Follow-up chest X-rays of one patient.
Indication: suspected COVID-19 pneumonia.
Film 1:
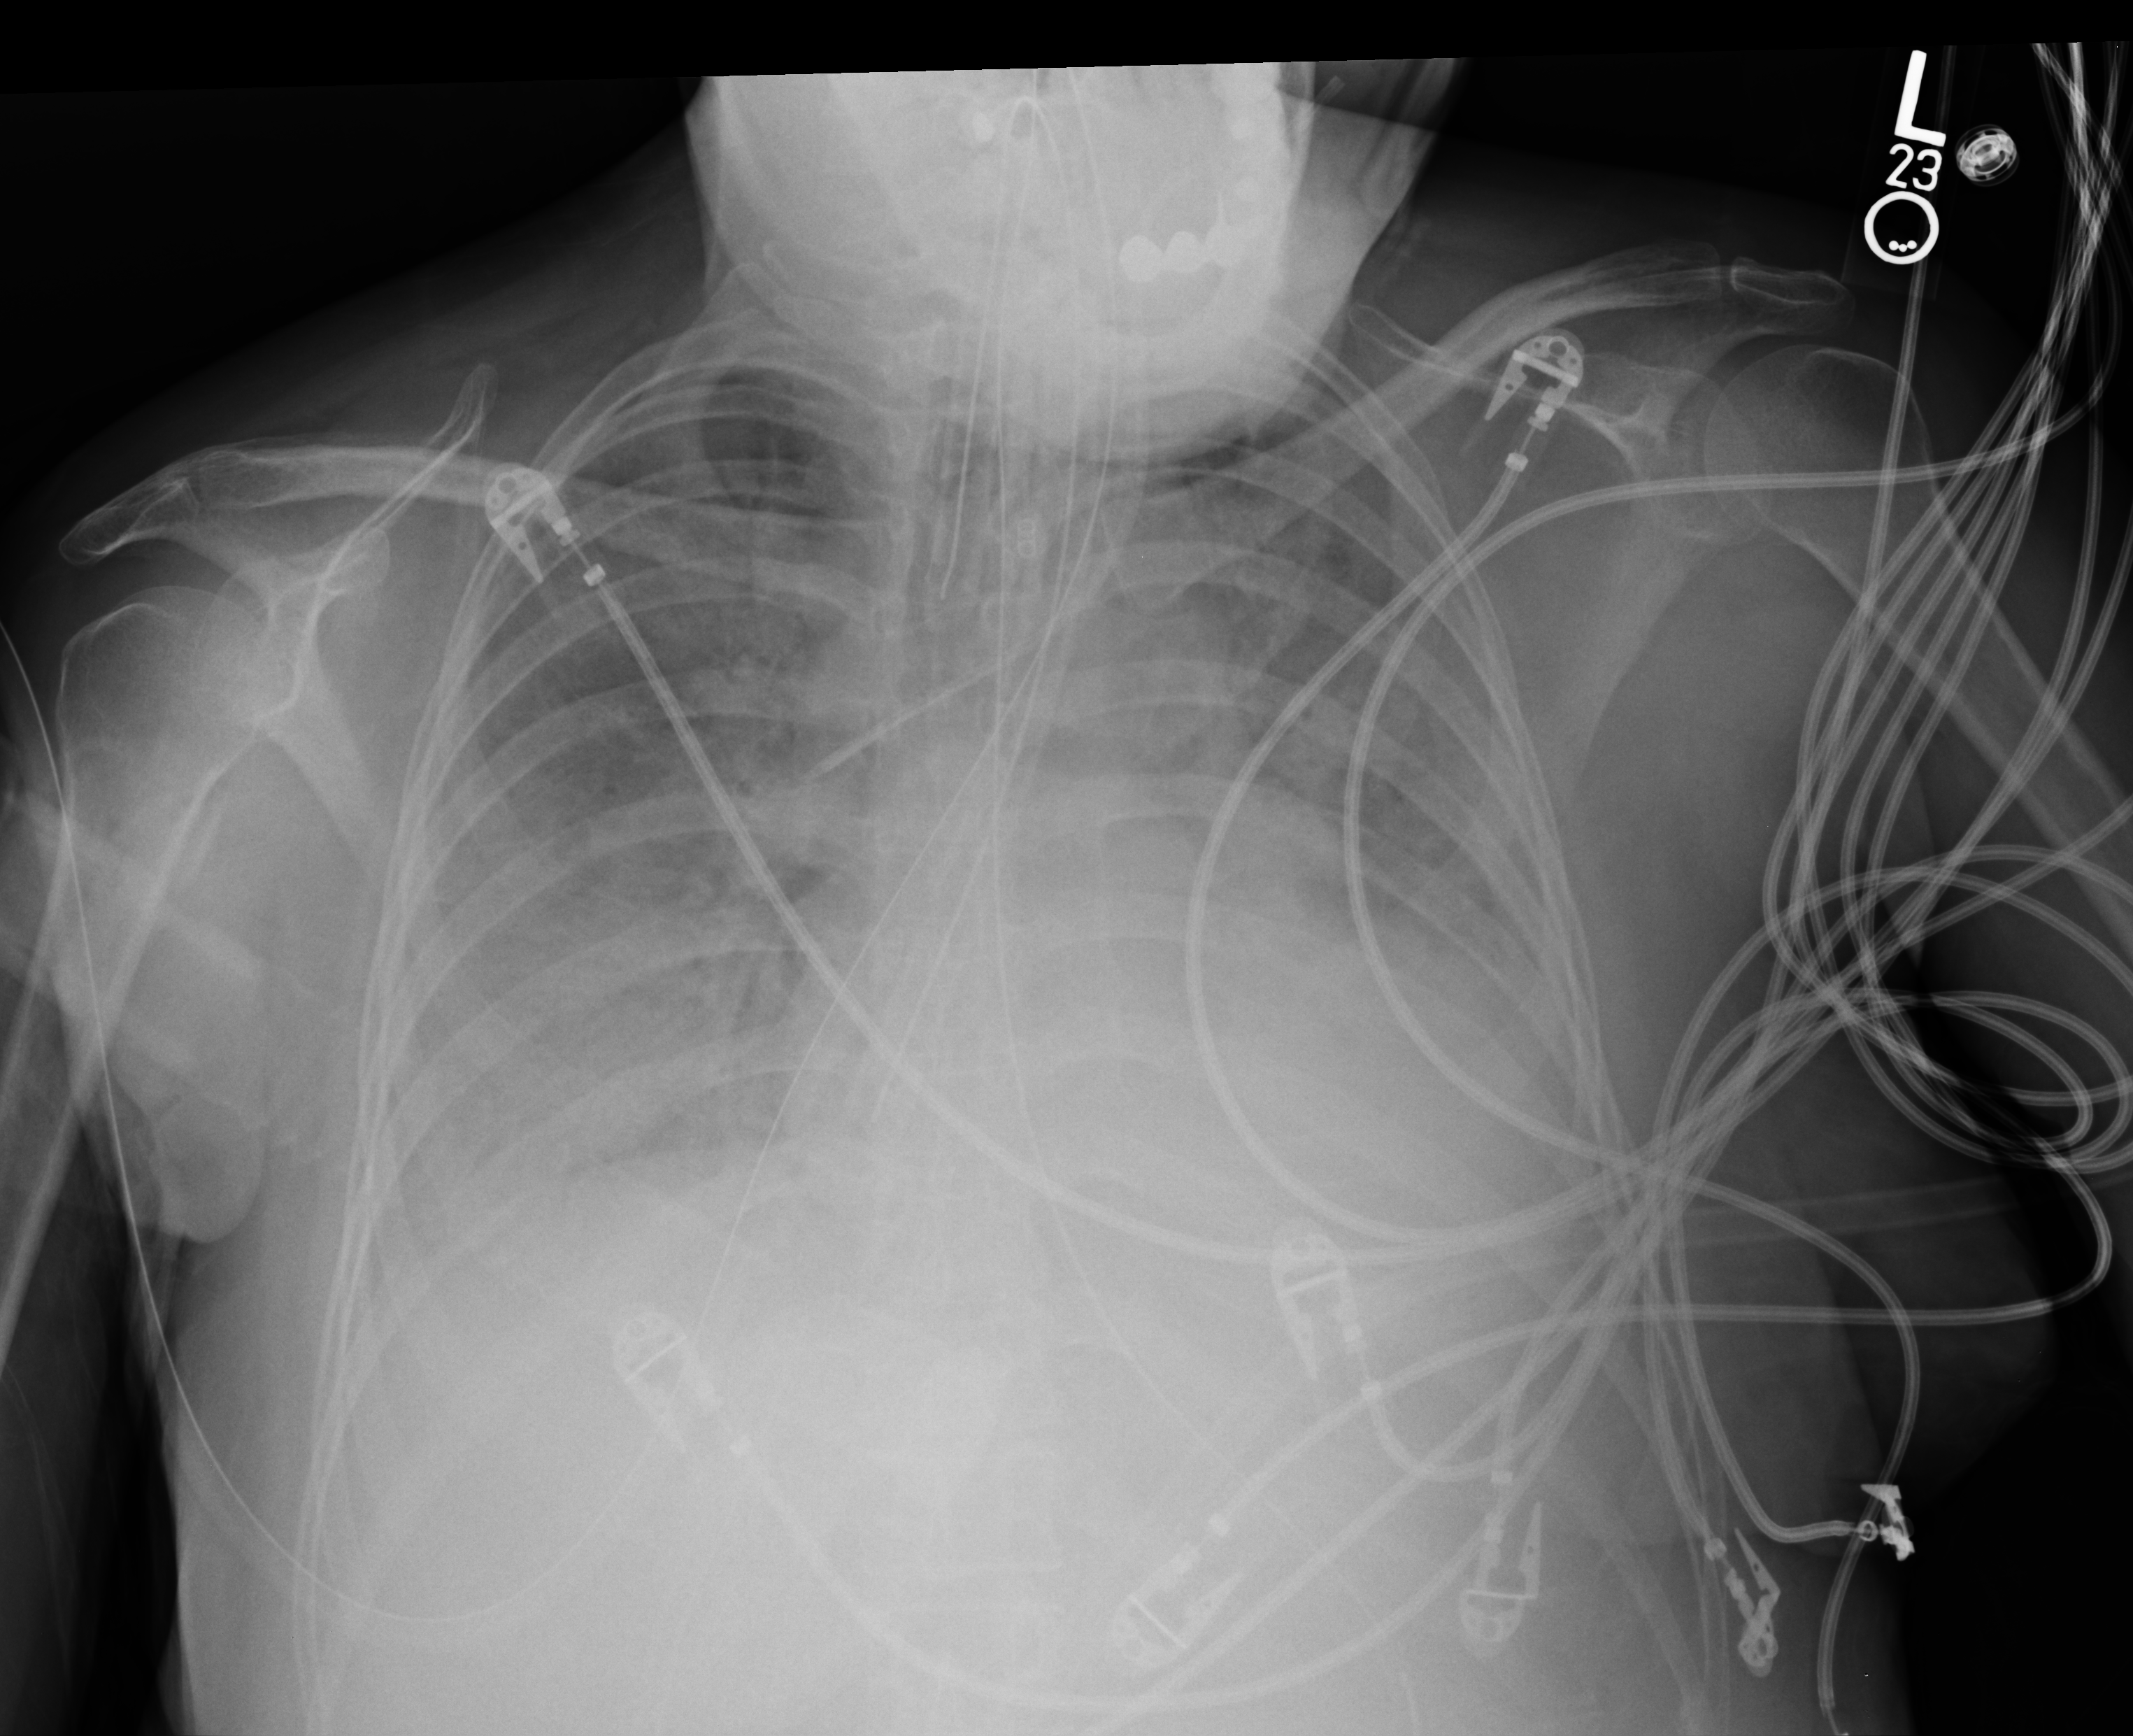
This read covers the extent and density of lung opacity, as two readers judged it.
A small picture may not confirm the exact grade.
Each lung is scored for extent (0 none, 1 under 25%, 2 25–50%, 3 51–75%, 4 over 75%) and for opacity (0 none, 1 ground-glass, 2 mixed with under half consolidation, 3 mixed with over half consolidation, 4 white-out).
Reader 1: extent right 4, left 4 (total 8); opacity right 3, left 3 (total 6).
Reader 2: extent right 4, left 4 (total 8); opacity right 2, left 2 (total 4).
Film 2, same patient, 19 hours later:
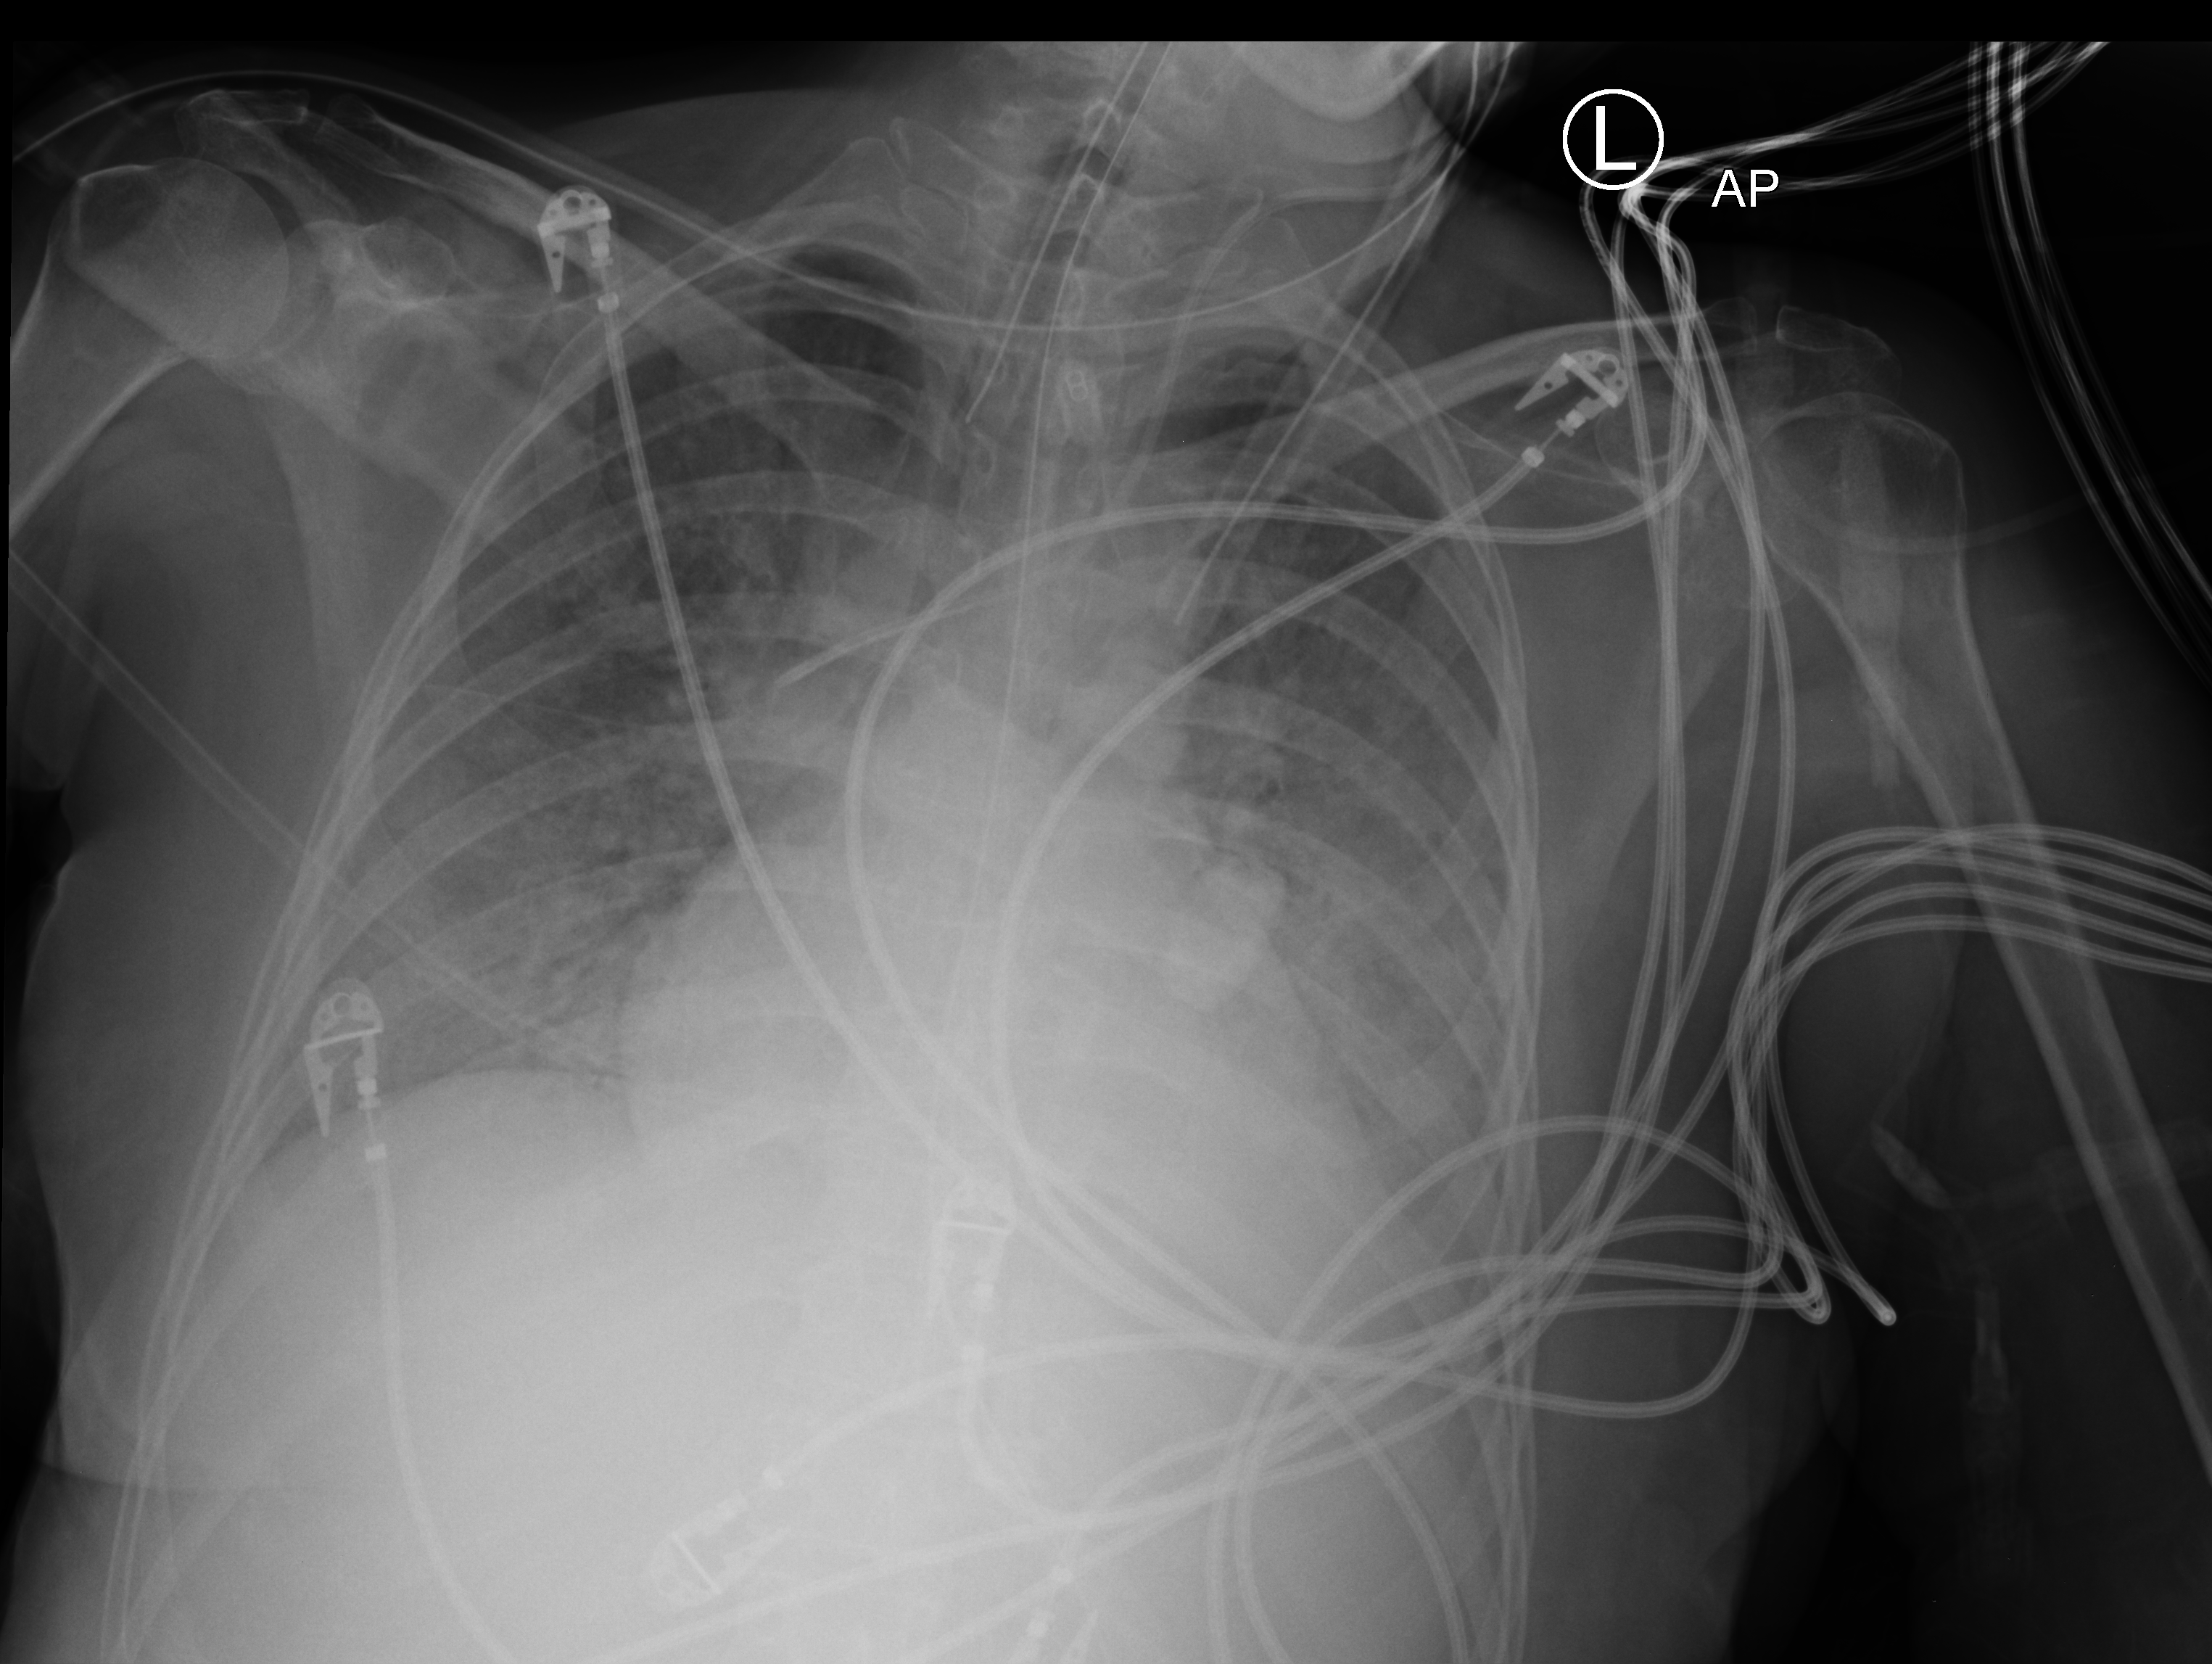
Reader 1: extent right 4, left 4 (total 8); opacity right 2, left 2 (total 4).
Reader 2: extent right 4, left 4 (total 8); opacity right 1, left 1 (total 2).
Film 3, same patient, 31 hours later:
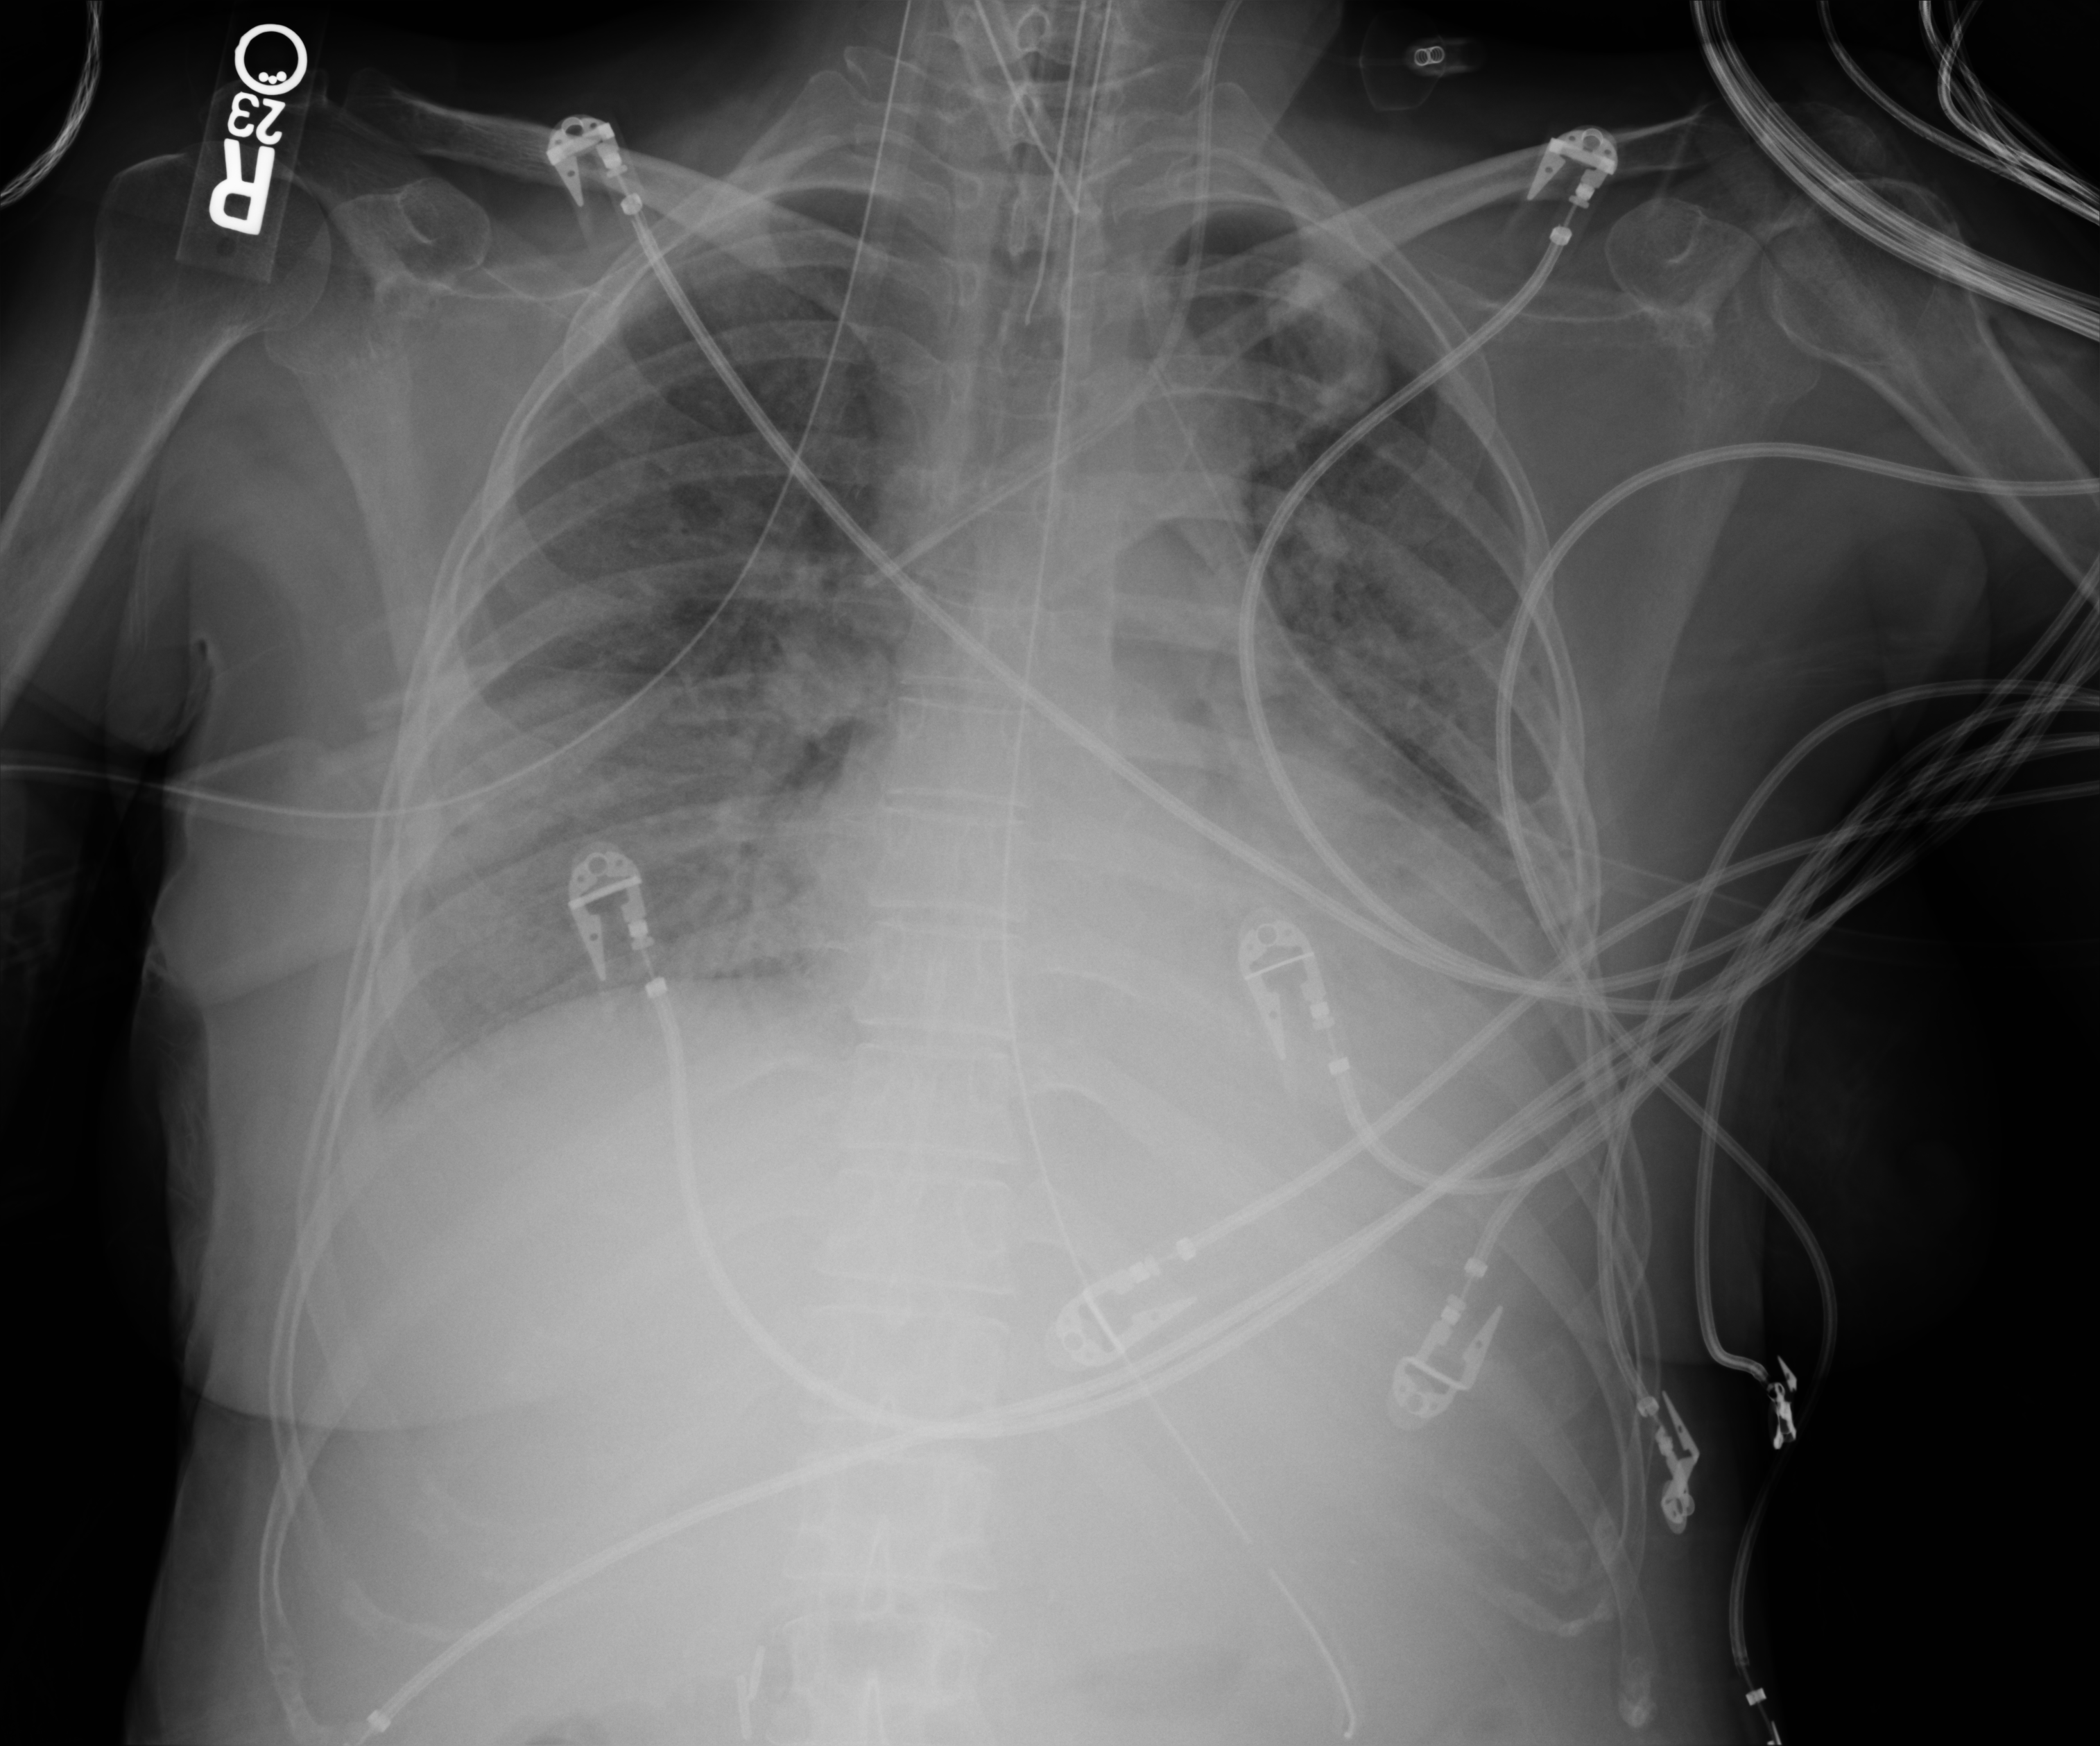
Reader 1: extent right 4, left 4 (total 8); opacity right 2, left 2 (total 4).
Reader 2: extent right 4, left 4 (total 8); opacity right 1, left 1 (total 2).
The first and last films have the same mean total extent, 8 of 8.